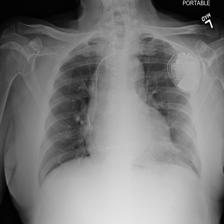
Frontal chest radiograph.
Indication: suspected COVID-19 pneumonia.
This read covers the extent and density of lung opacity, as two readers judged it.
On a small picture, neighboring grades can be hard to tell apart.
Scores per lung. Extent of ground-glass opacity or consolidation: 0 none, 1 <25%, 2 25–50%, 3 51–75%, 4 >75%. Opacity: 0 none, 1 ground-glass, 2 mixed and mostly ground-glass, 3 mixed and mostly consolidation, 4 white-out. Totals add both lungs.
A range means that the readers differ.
Right lung extent 0, opacity 0; left lung extent 0–2, opacity 0–1. Mean totals: extent 1 of 8, opacity 0.5 of 8.